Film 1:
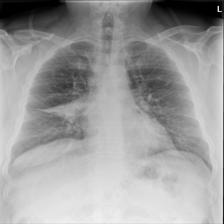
Frontal chest radiograph.
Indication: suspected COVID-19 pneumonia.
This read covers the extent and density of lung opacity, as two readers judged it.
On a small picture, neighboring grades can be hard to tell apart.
Right lung: mixed opacity, mostly ground-glass, involving under 25%. Left lung: clear.
Note: atelectasis.
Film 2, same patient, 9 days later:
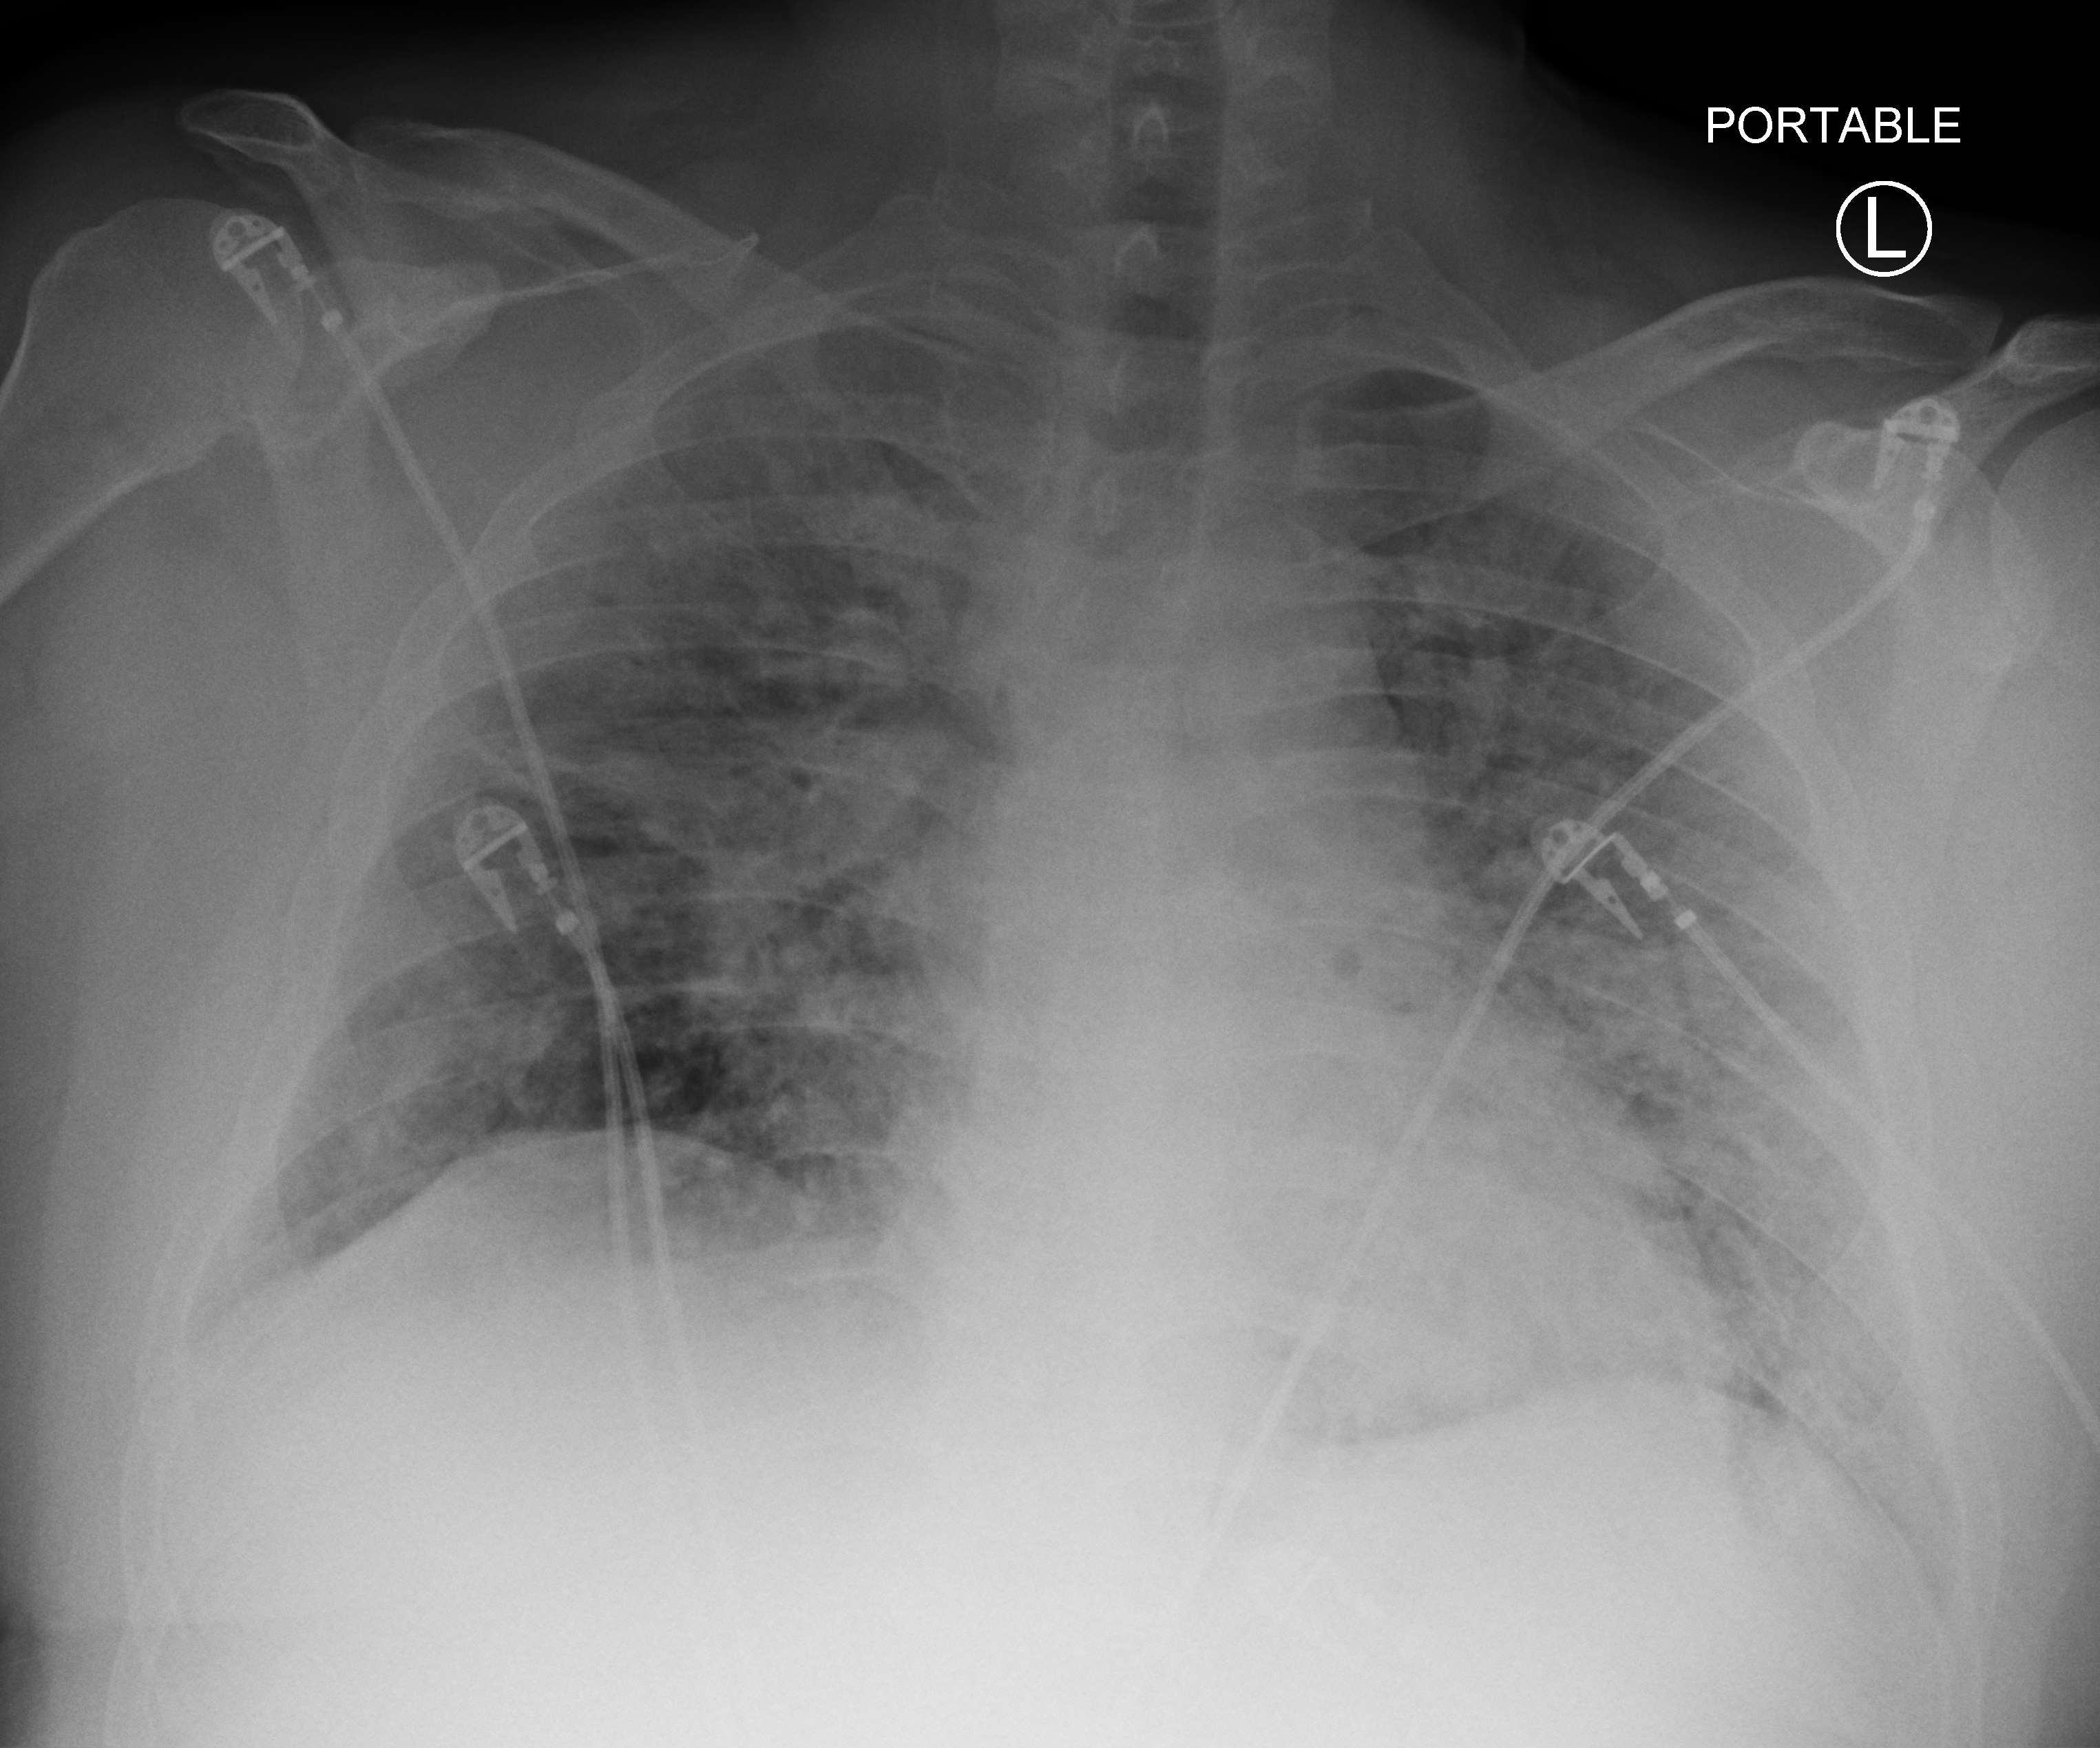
Right lung: mixed opacity, mostly consolidation, involving over 75%. Left lung: mixed opacity, mostly consolidation, involving over 75%.
Mean total extent rose from 1 of 8 on the first film to 8 on the last.